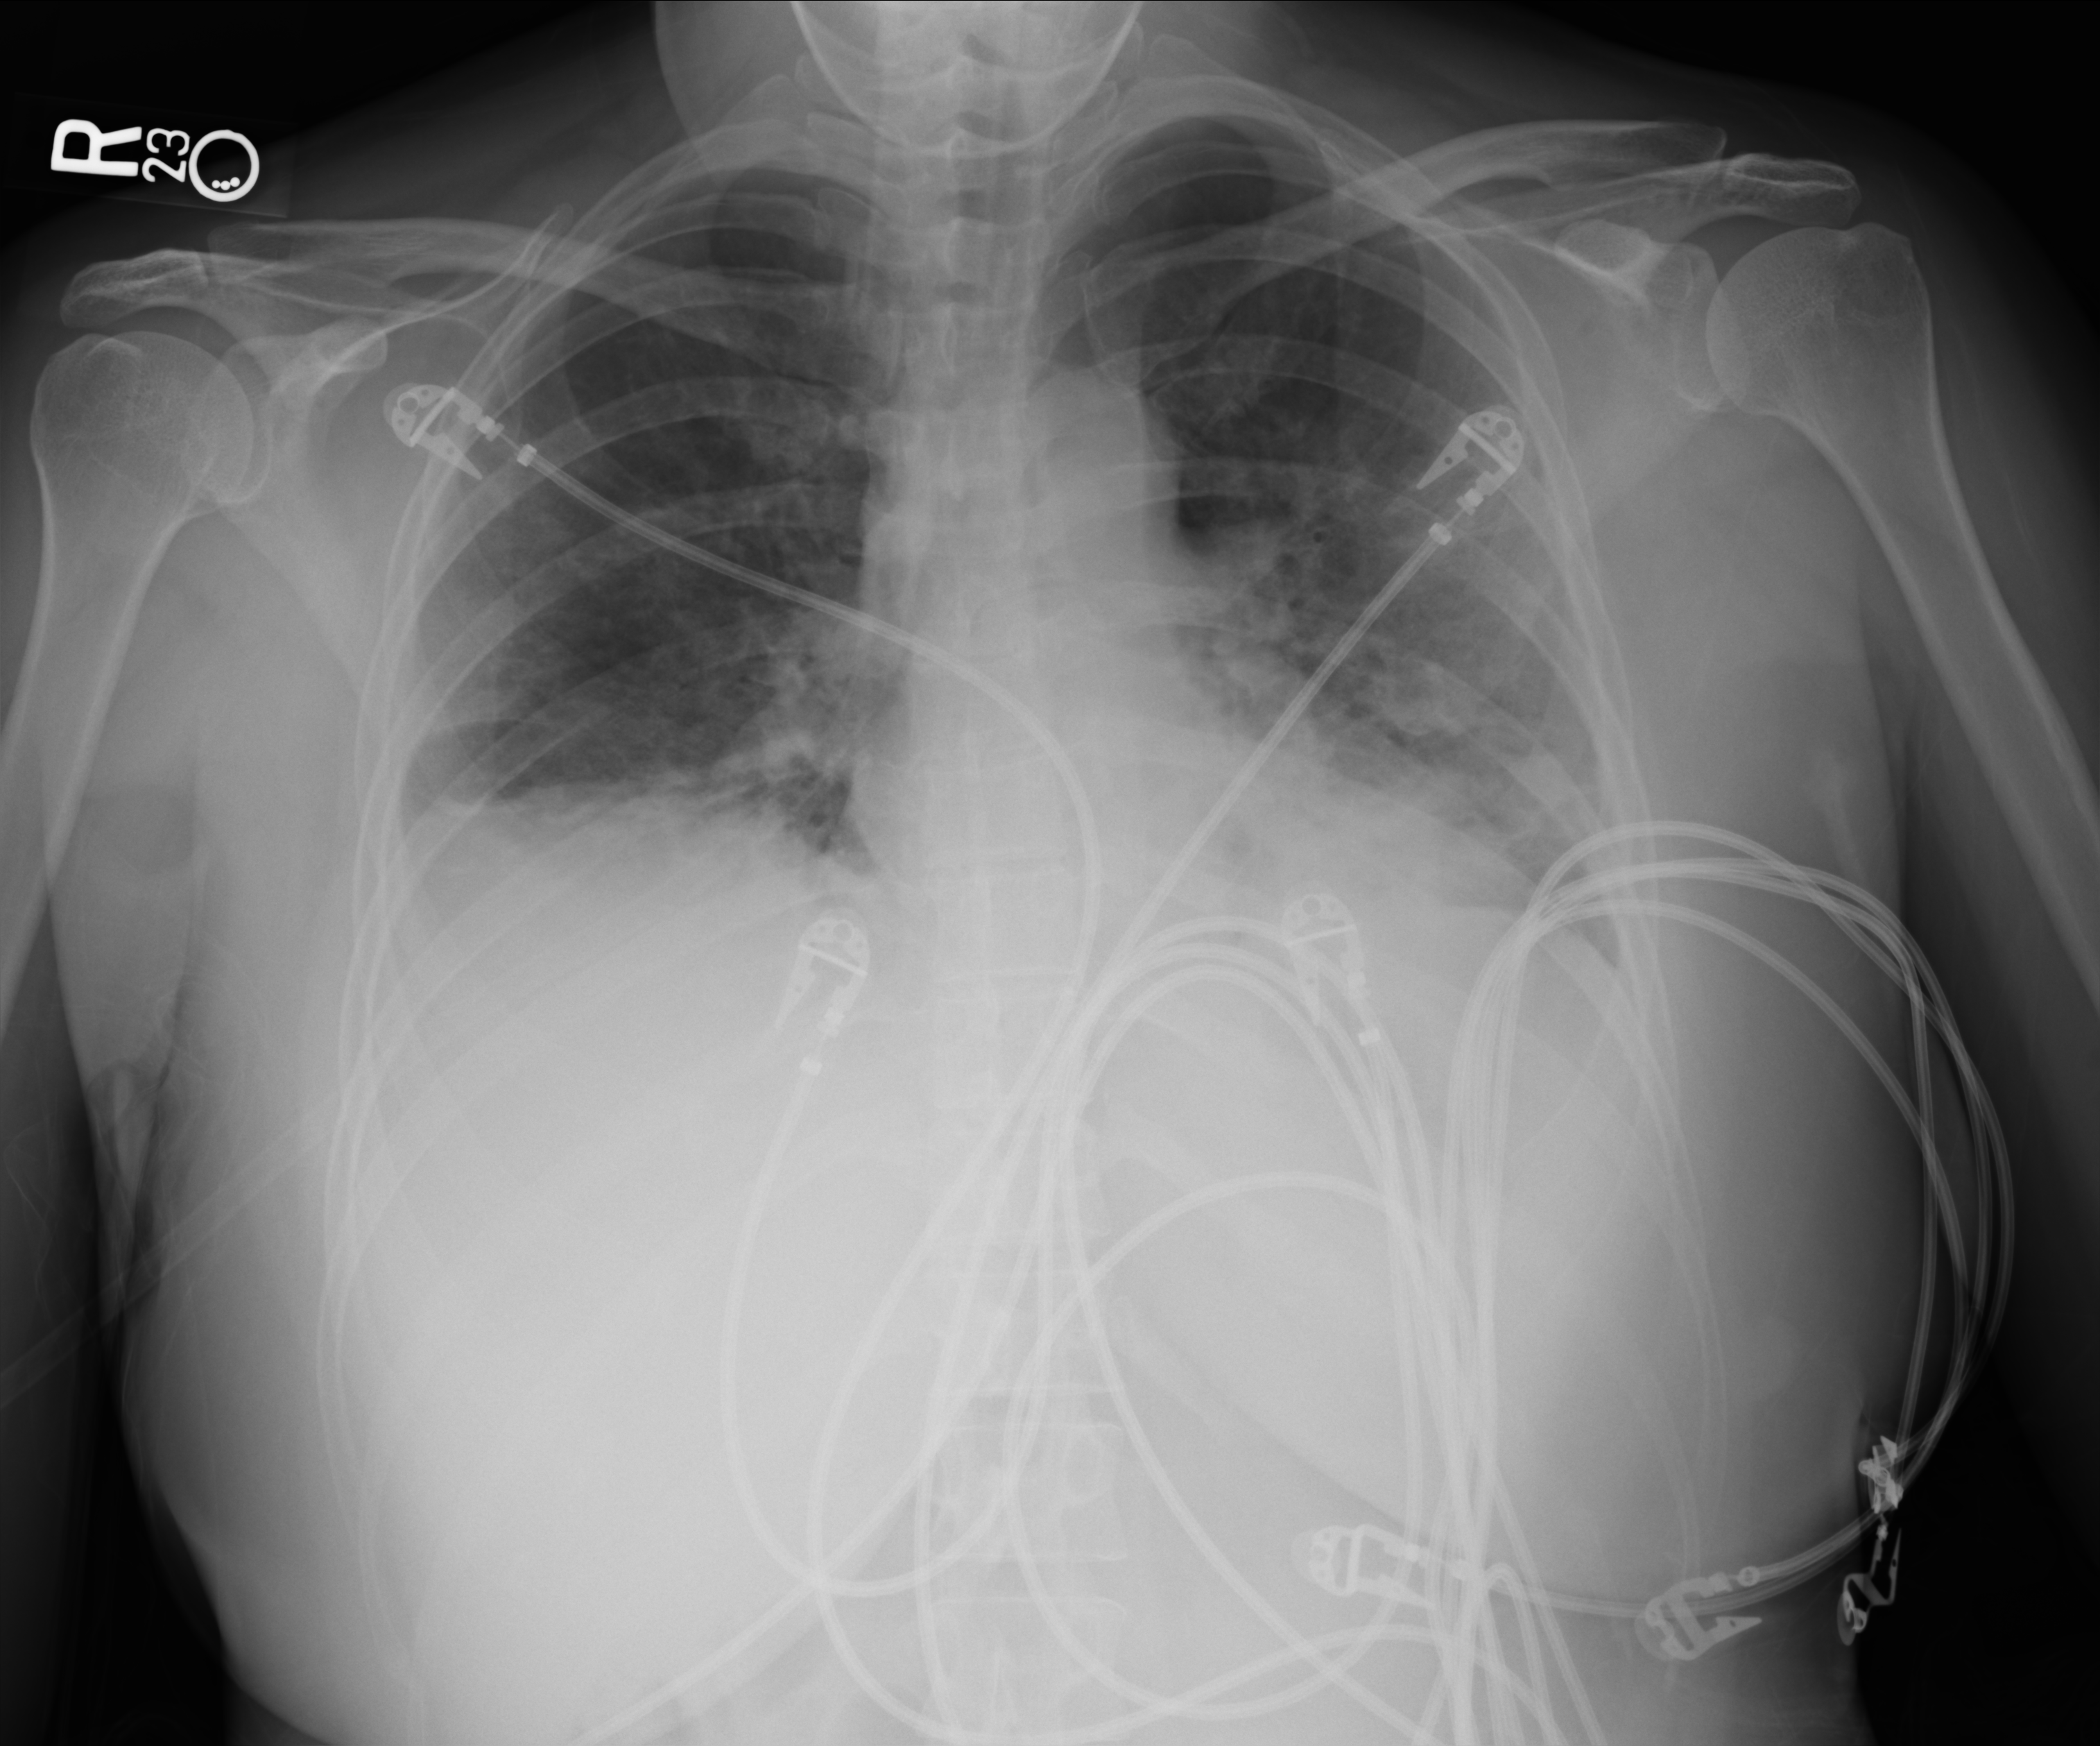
Chest X-ray, frontal view.
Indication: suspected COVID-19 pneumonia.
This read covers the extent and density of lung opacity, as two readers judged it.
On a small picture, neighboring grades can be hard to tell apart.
Right lung: one reader saw mixed opacity, mostly consolidation, involving under 25%; the other saw mixed opacity, mostly ground-glass, involving under 25%. Left lung: one reader saw mixed opacity, mostly consolidation, involving 25–50%; the other saw mixed opacity, mostly ground-glass, involving 51–75%.